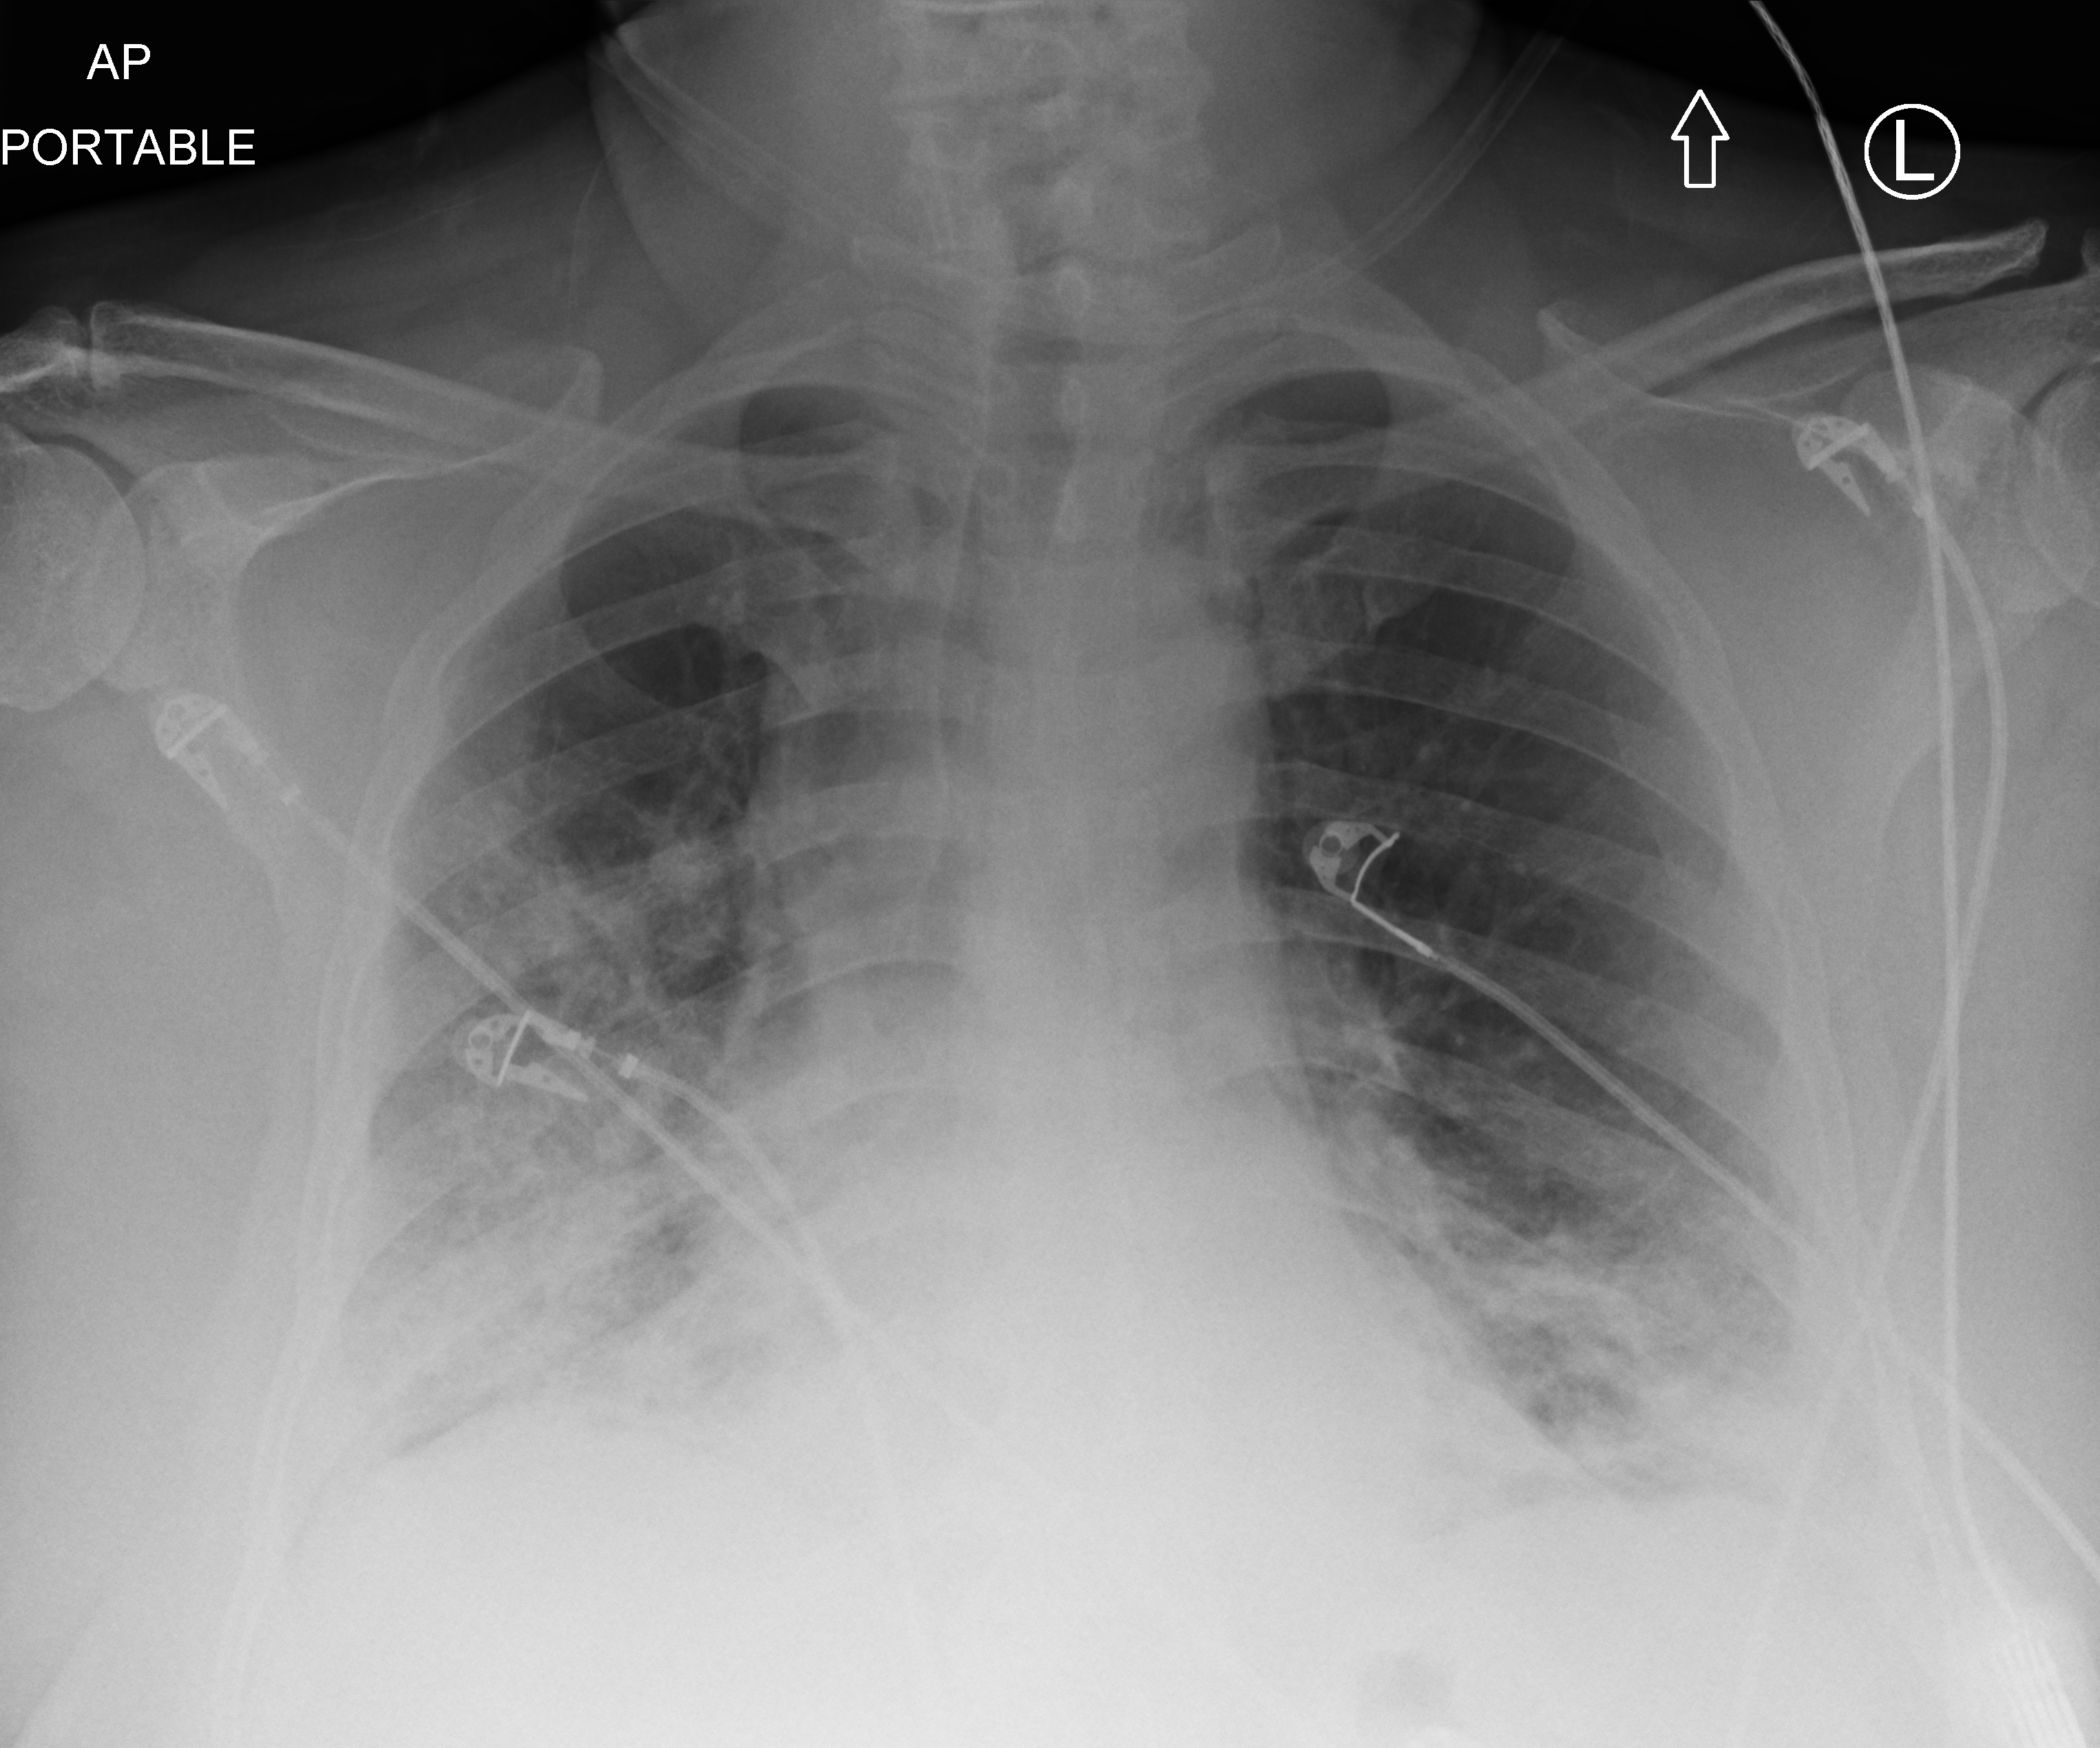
Chest X-ray, frontal view.
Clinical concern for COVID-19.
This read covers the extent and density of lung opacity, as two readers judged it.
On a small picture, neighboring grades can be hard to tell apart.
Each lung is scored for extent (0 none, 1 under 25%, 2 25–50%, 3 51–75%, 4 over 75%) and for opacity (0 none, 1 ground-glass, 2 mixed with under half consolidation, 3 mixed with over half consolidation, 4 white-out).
{"reads": [{"right_extent": 3, "right_opacity": 3, "left_extent": 2, "left_opacity": 2}, {"right_extent": 3, "right_opacity": 3, "left_extent": 3, "left_opacity": 2}]}